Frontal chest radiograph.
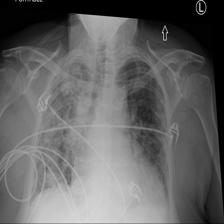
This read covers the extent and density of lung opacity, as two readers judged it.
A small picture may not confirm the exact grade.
Right lung: mixed opacity, mostly consolidation, involving over 75%. Left lung: one reader saw ground-glass opacity, involving 51–75%; the other saw mixed opacity, mostly ground-glass, involving 51–75%.